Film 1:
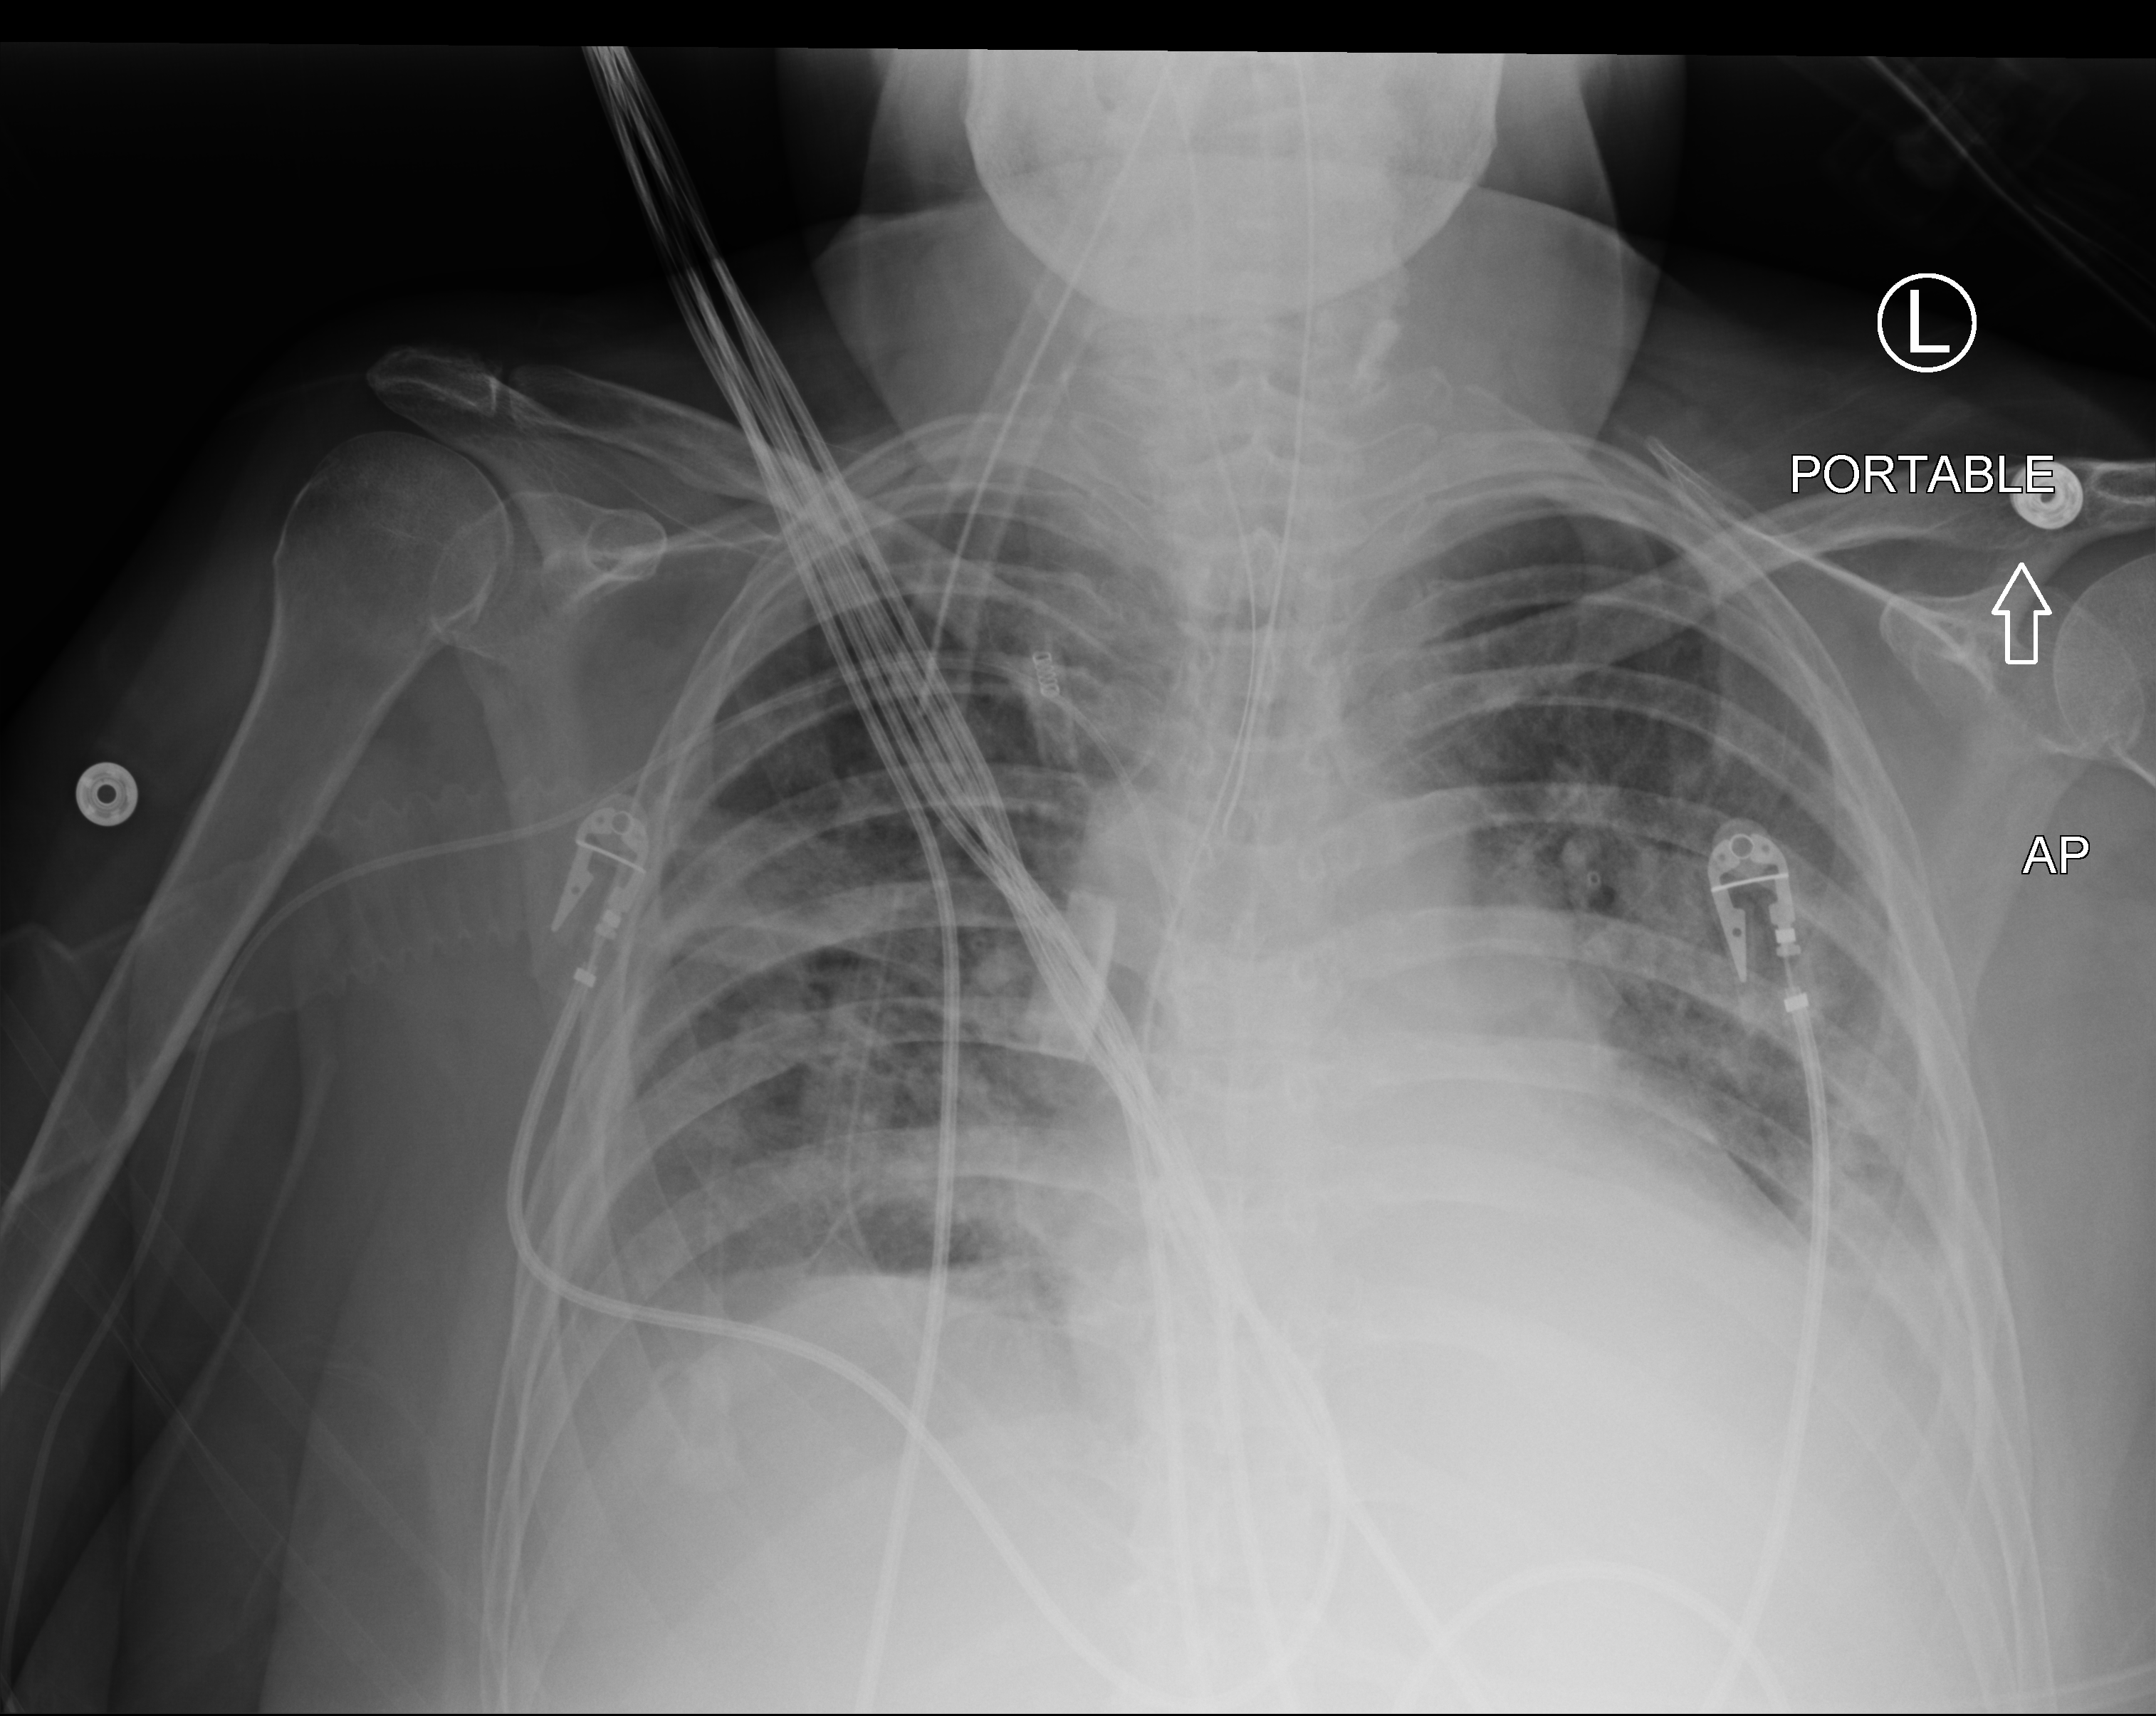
Chest X-ray, frontal view.
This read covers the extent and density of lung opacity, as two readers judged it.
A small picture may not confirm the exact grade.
Right lung: mixed opacity, mostly ground-glass, involving 25–75% (readers differ). Left lung: one reader saw mixed opacity, mostly ground-glass, involving 51–75%; the other saw mixed opacity, mostly consolidation, involving 51–75%.
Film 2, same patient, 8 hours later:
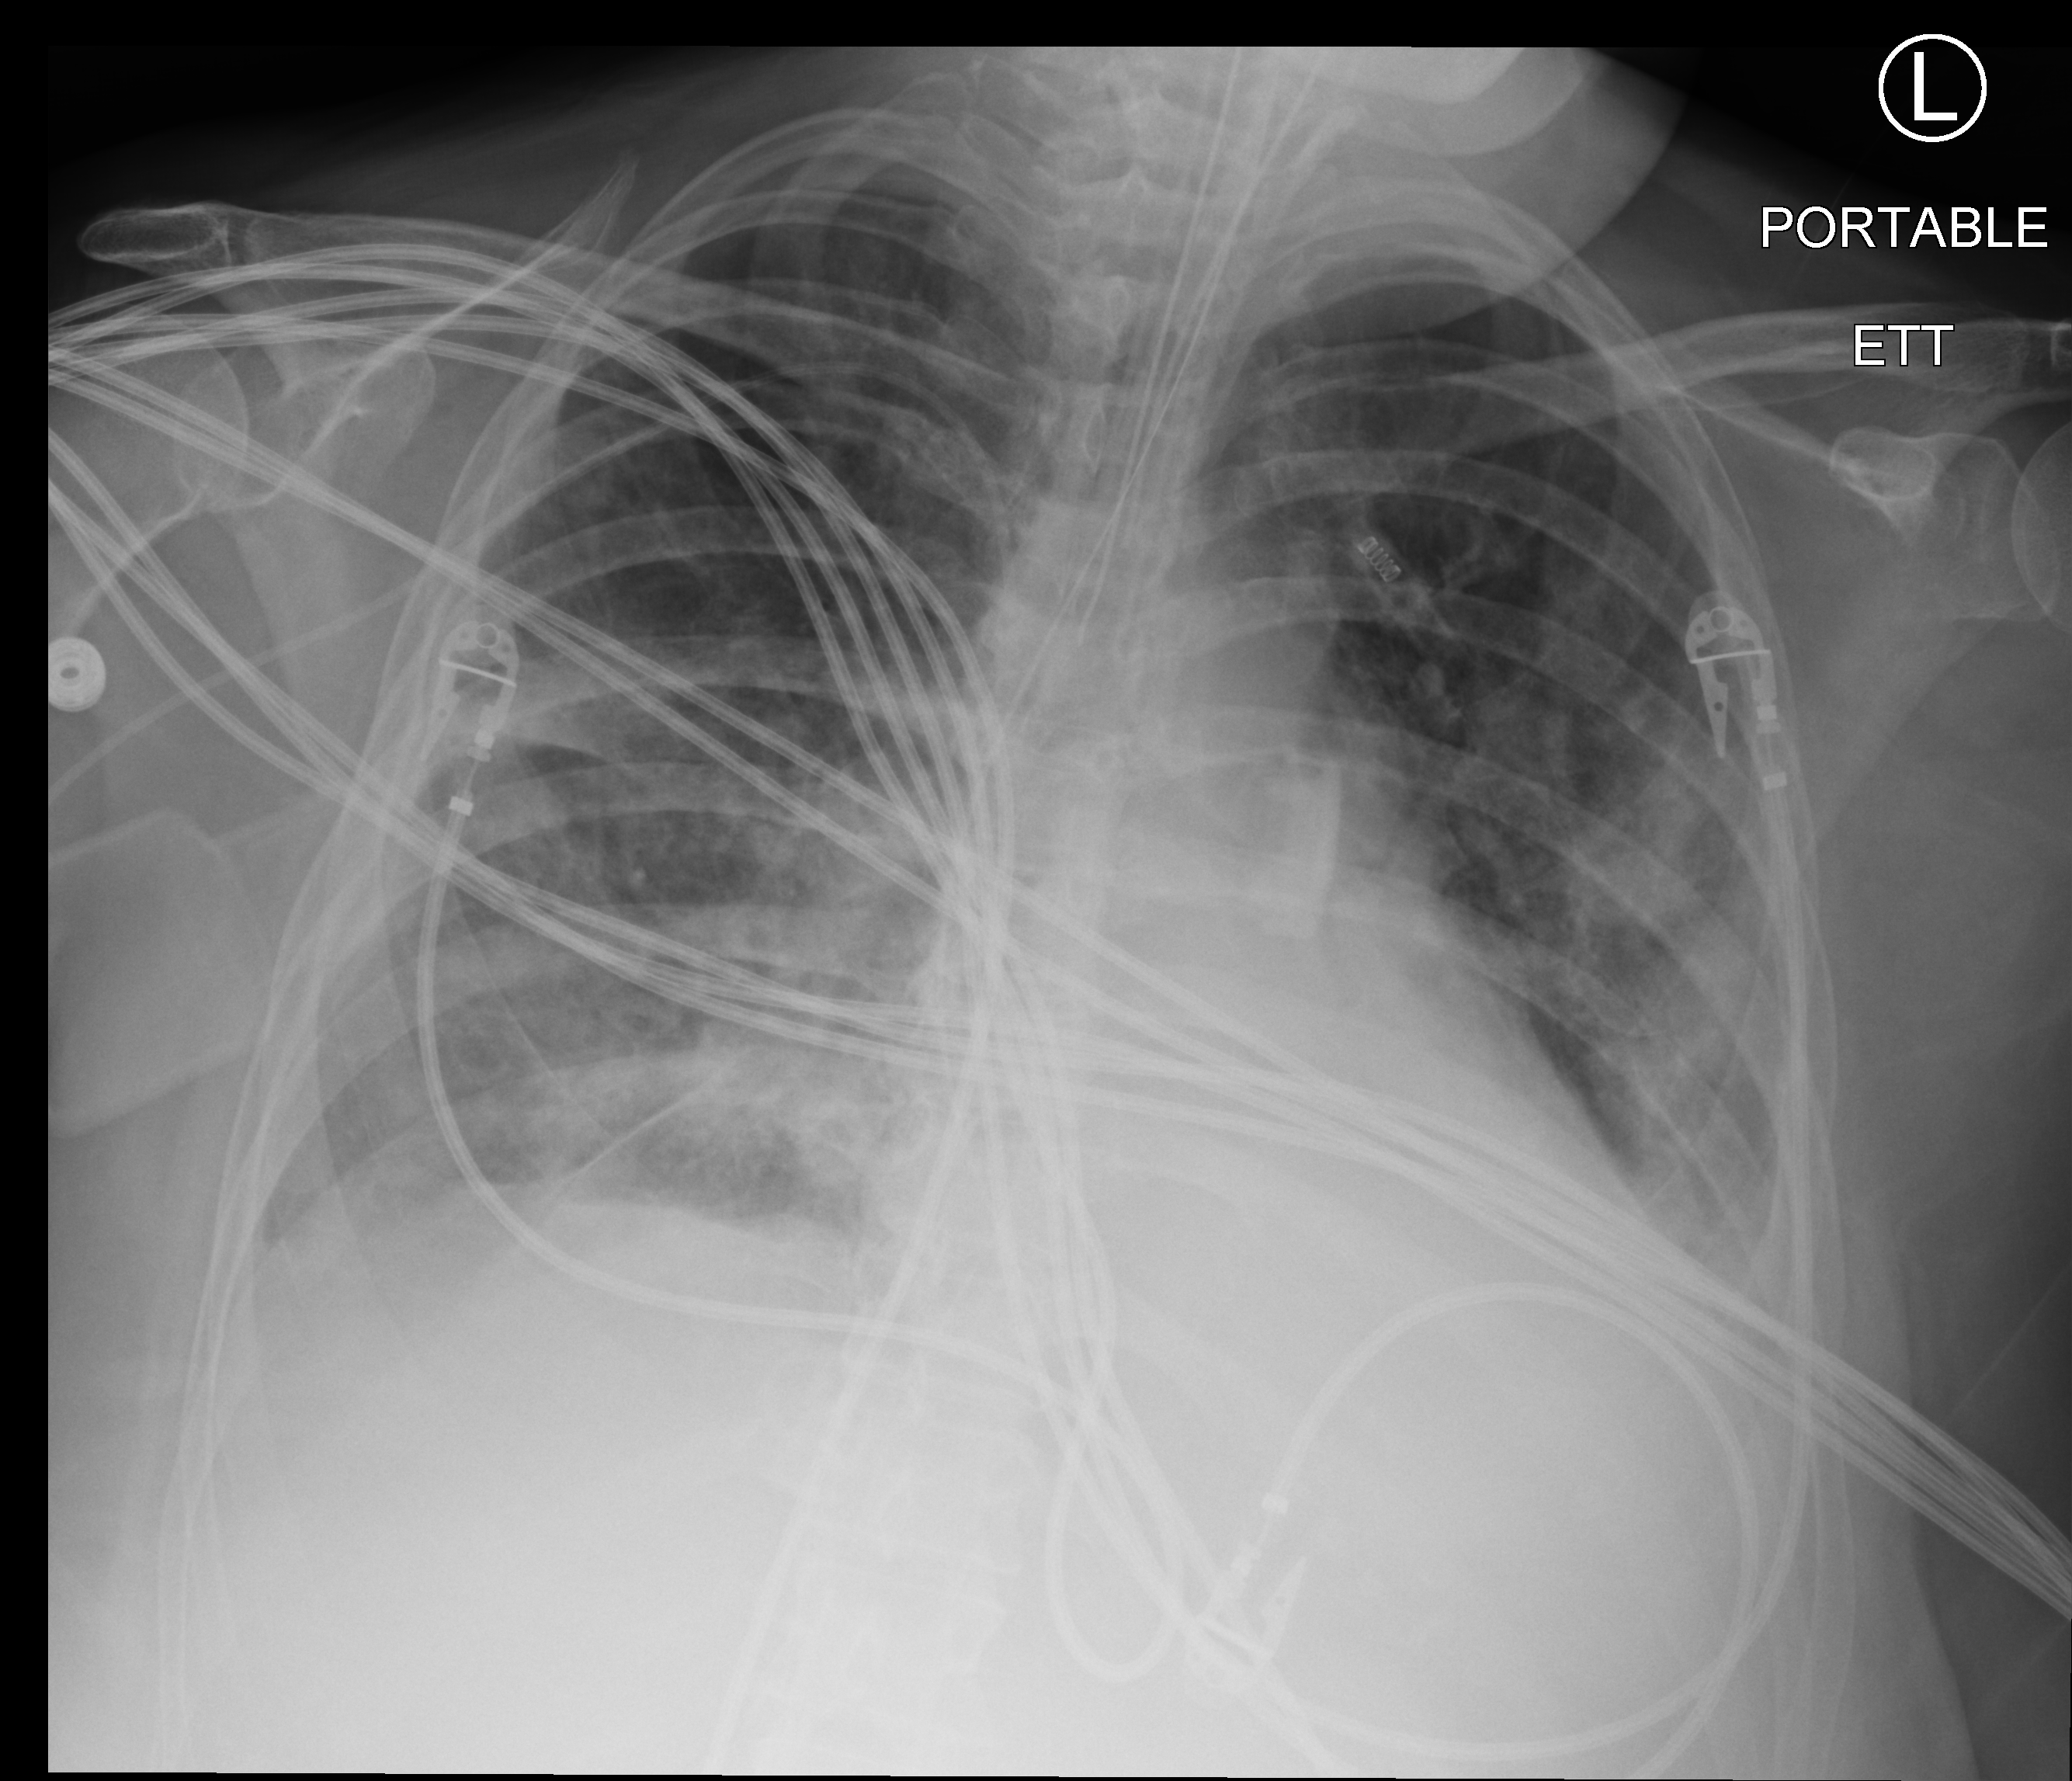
Right lung: mixed opacity, mostly ground-glass, involving 51–75%. Left lung: one reader saw mixed opacity, mostly ground-glass, involving 51–75%; the other saw mixed opacity, mostly consolidation, involving 51–75%.
From the first film to the last, mean total extent rose from 5.5 to 6 of 8.